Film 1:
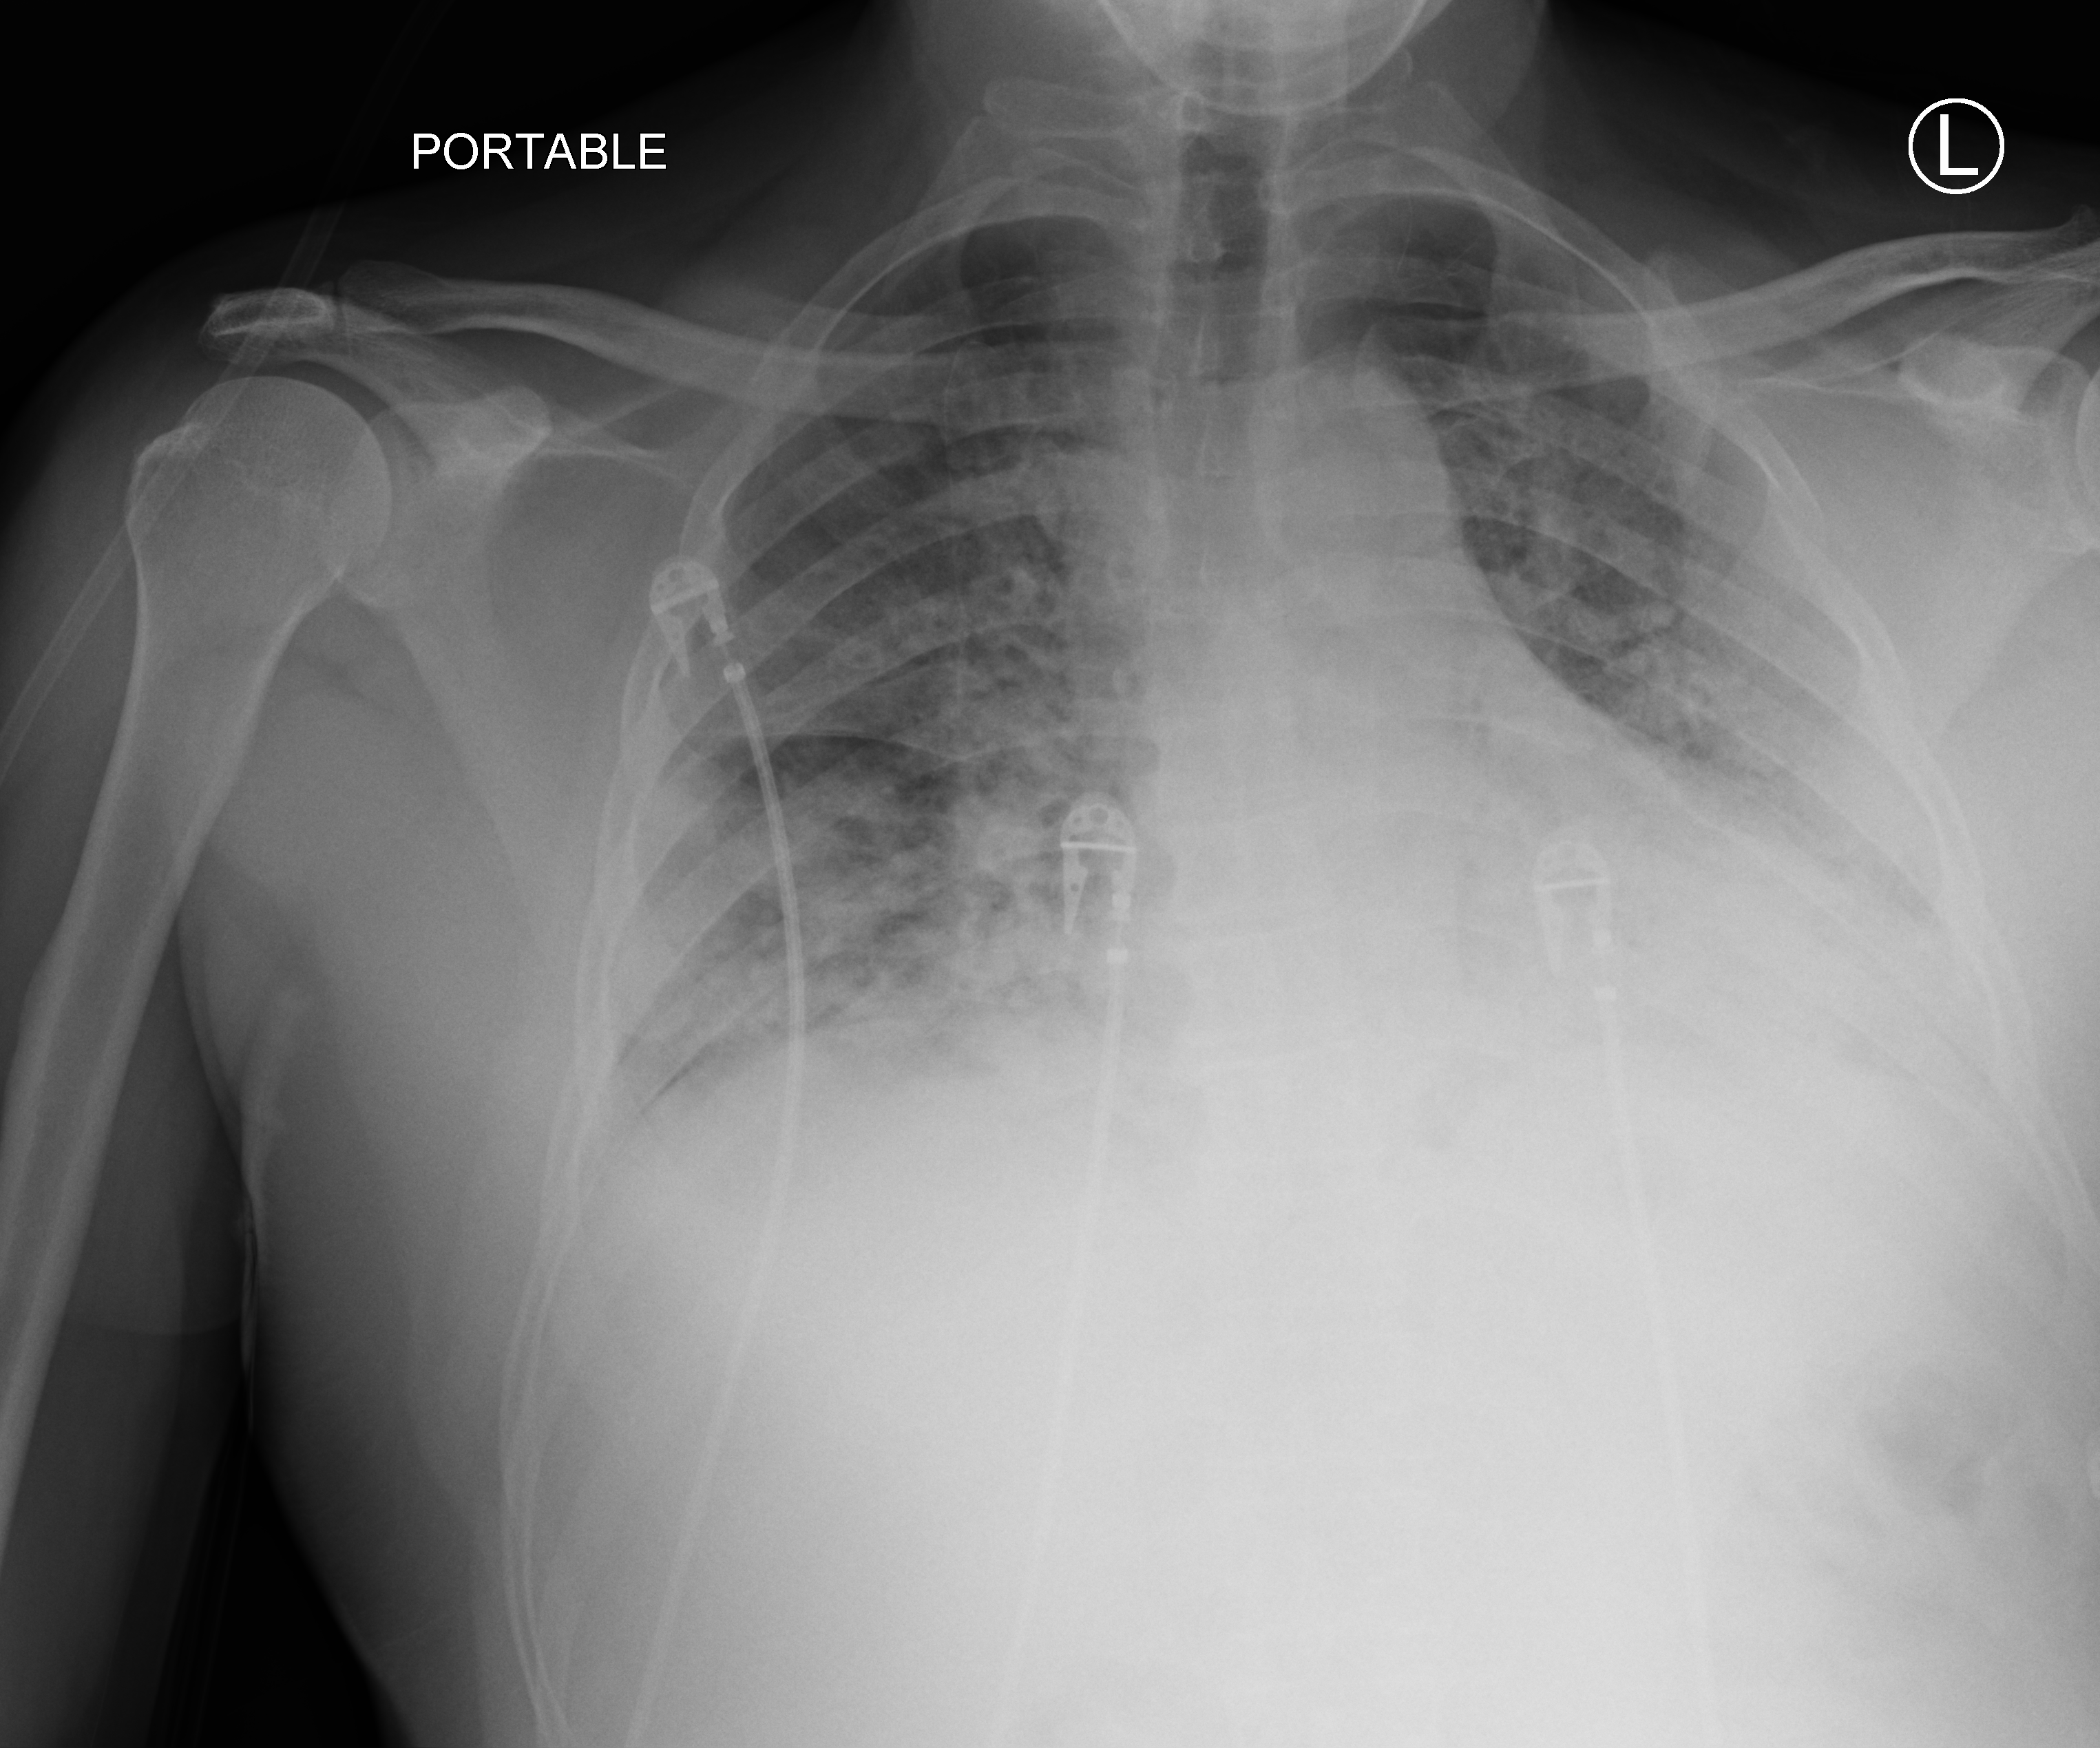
Chest X-ray, frontal view.
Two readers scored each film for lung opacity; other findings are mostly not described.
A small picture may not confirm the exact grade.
Right lung: mixed opacity, mostly consolidation, involving over 75%. Left lung: mixed opacity, mostly consolidation, involving over 75%.
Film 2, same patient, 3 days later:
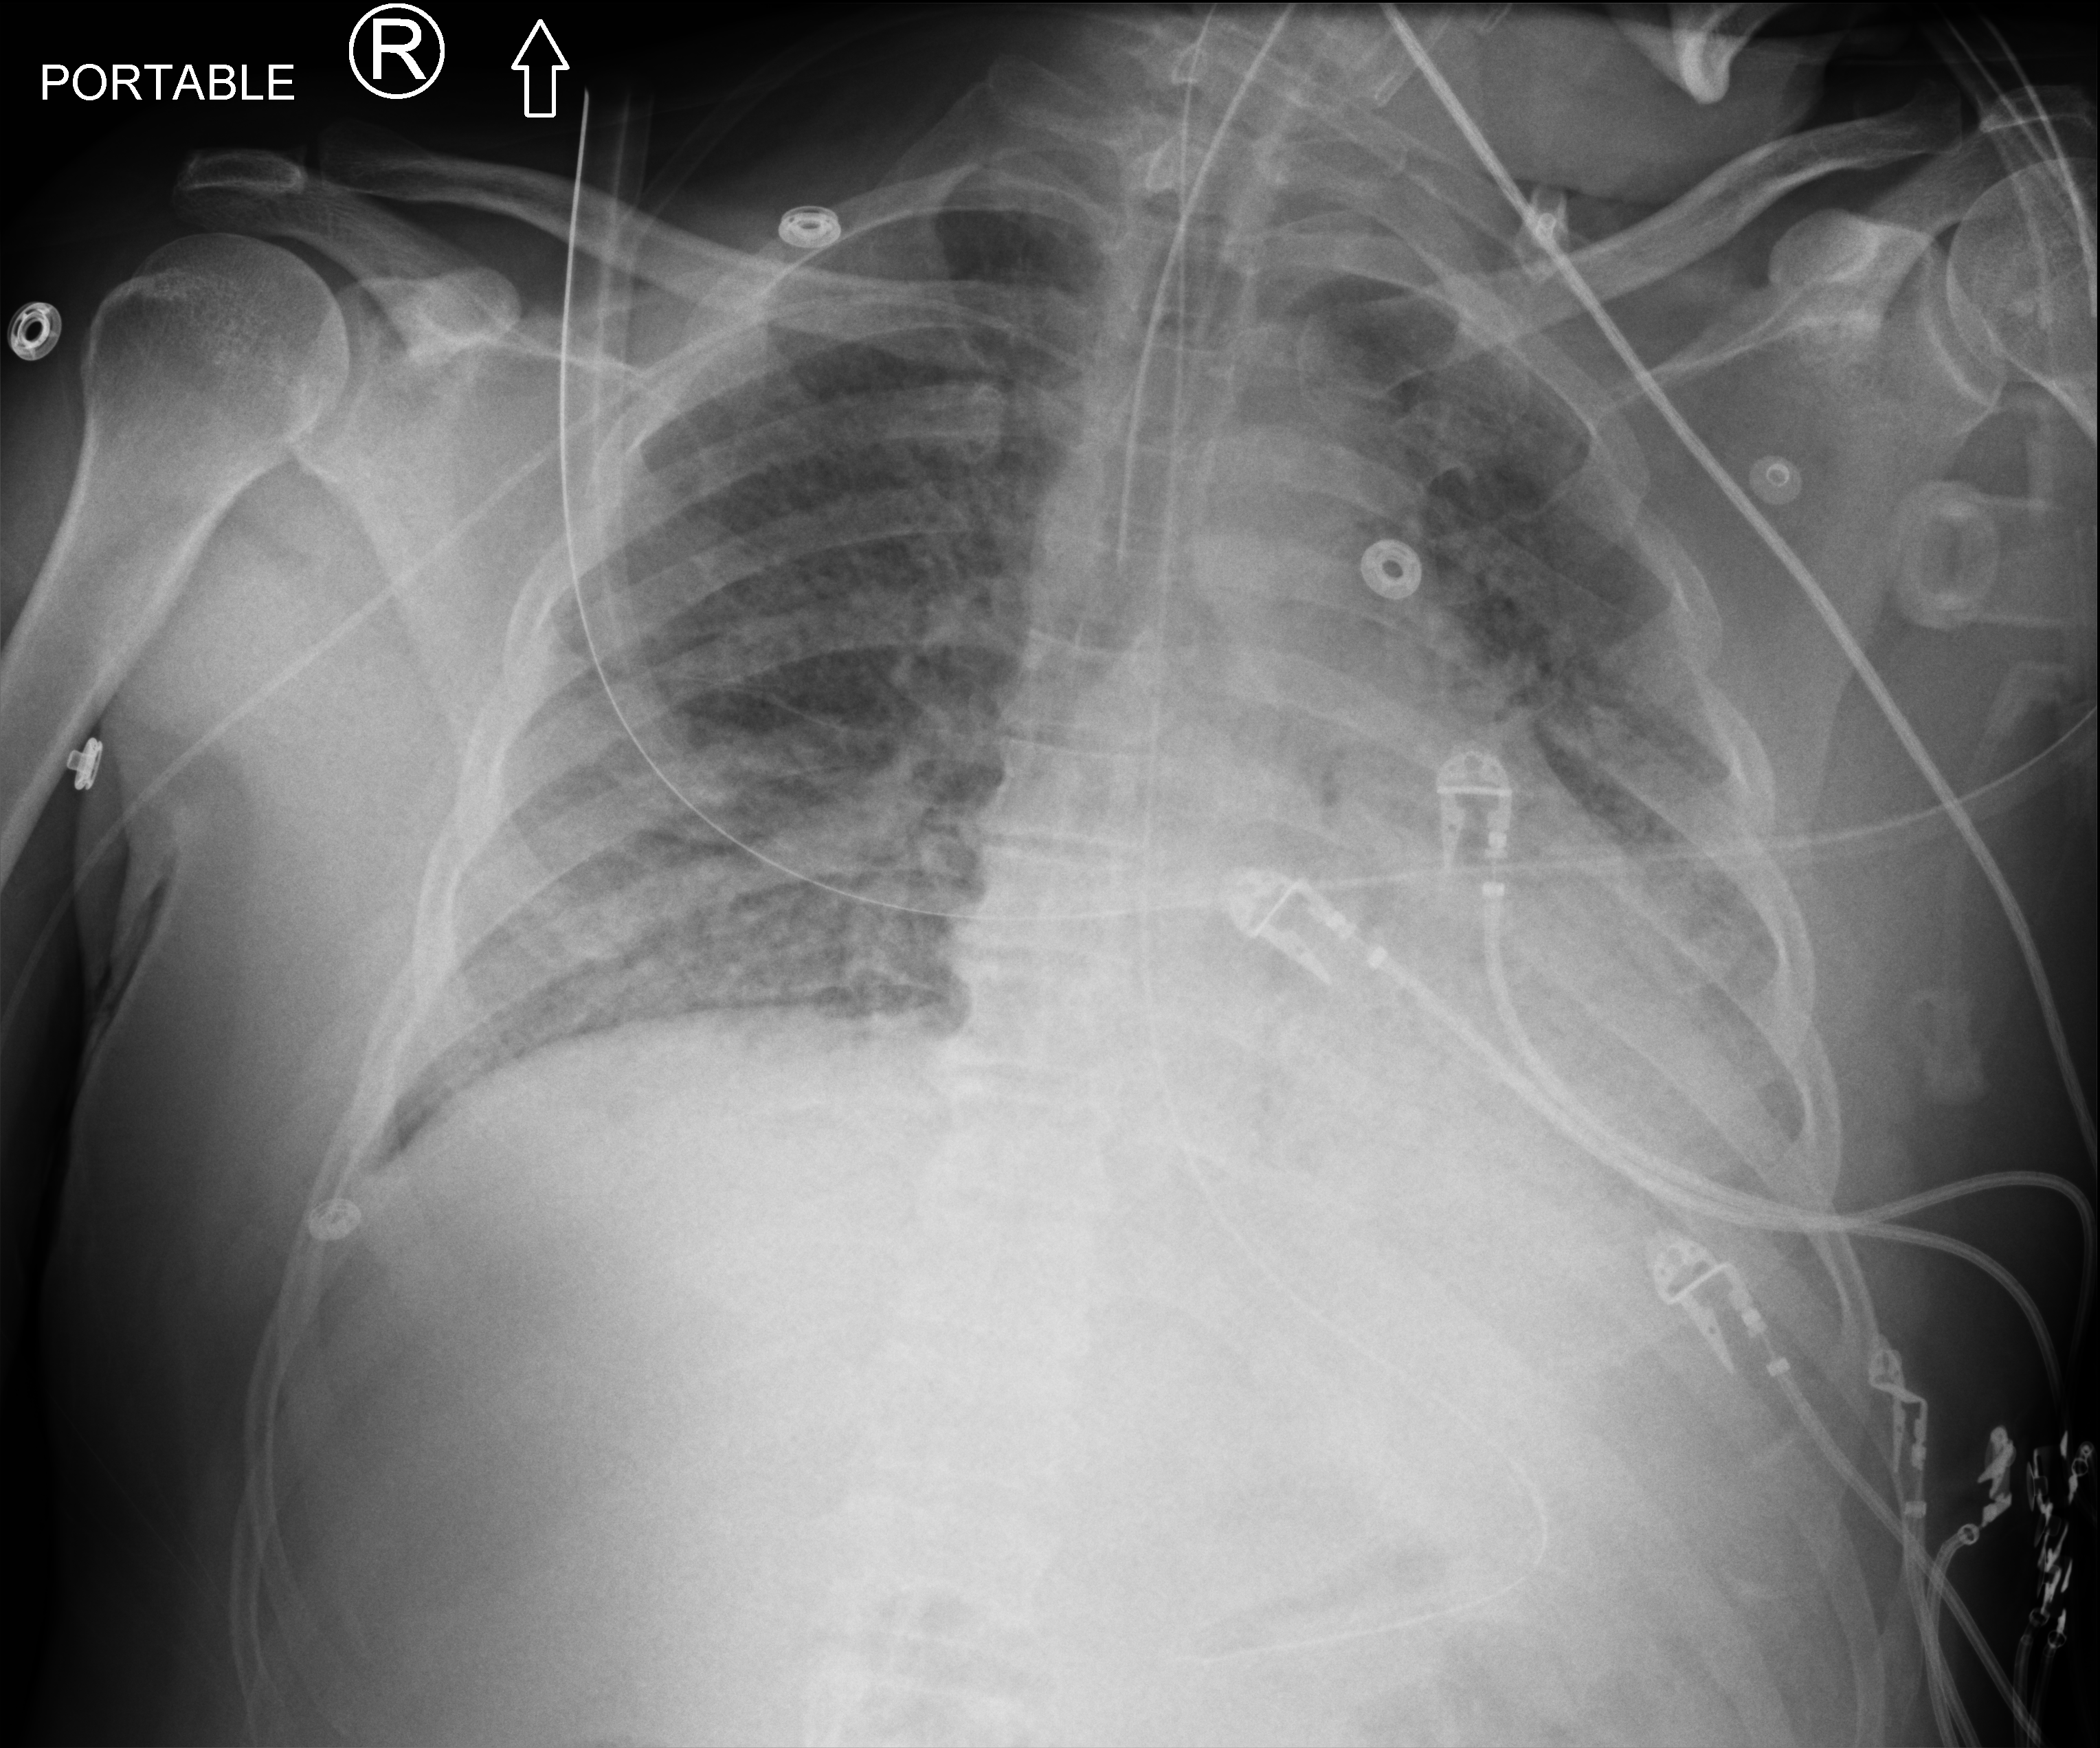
Right lung: mixed opacity, mostly ground-glass, involving over 75%. Left lung: one reader saw mixed opacity, mostly consolidation, involving over 75%; the other saw mixed opacity, mostly ground-glass, involving over 75%.
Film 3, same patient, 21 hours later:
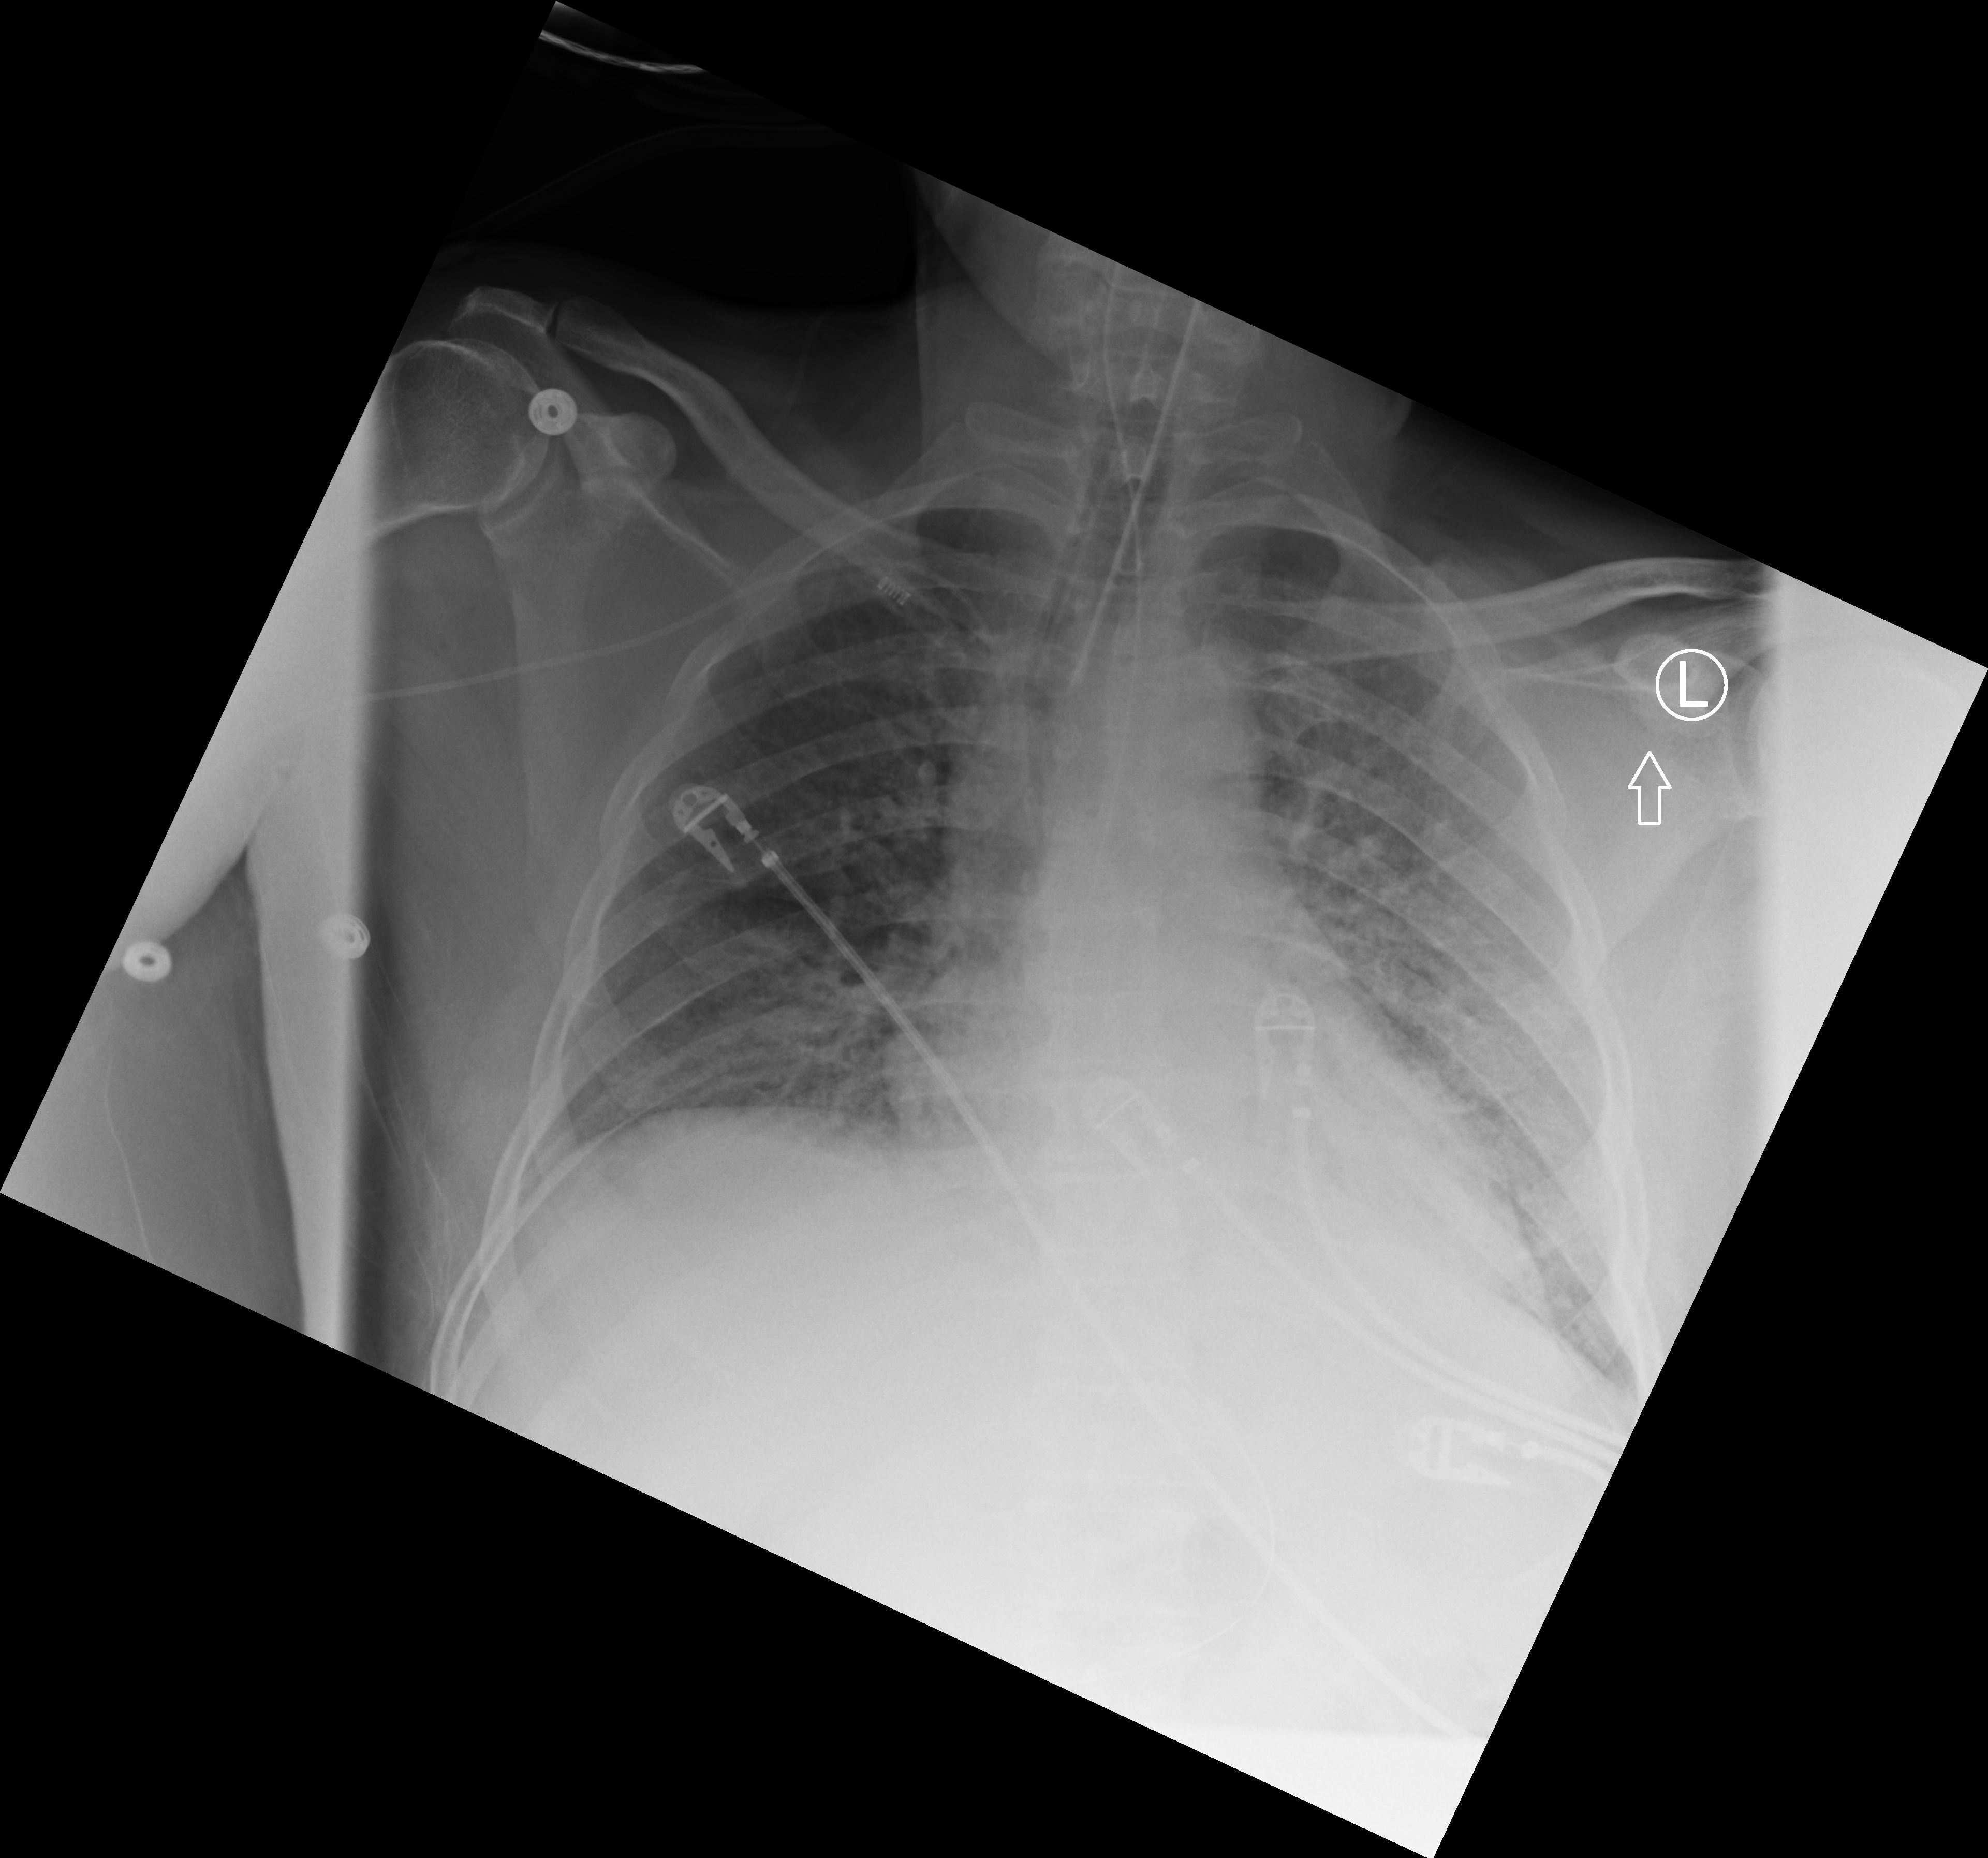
Right lung: mixed opacity, mostly ground-glass, involving 51–75%. Left lung: one reader saw mixed opacity, mostly consolidation, involving over 75%; the other saw mixed opacity, mostly ground-glass, involving over 75%.
Mean total extent fell from 8 of 8 on the first film to 7 on the last.